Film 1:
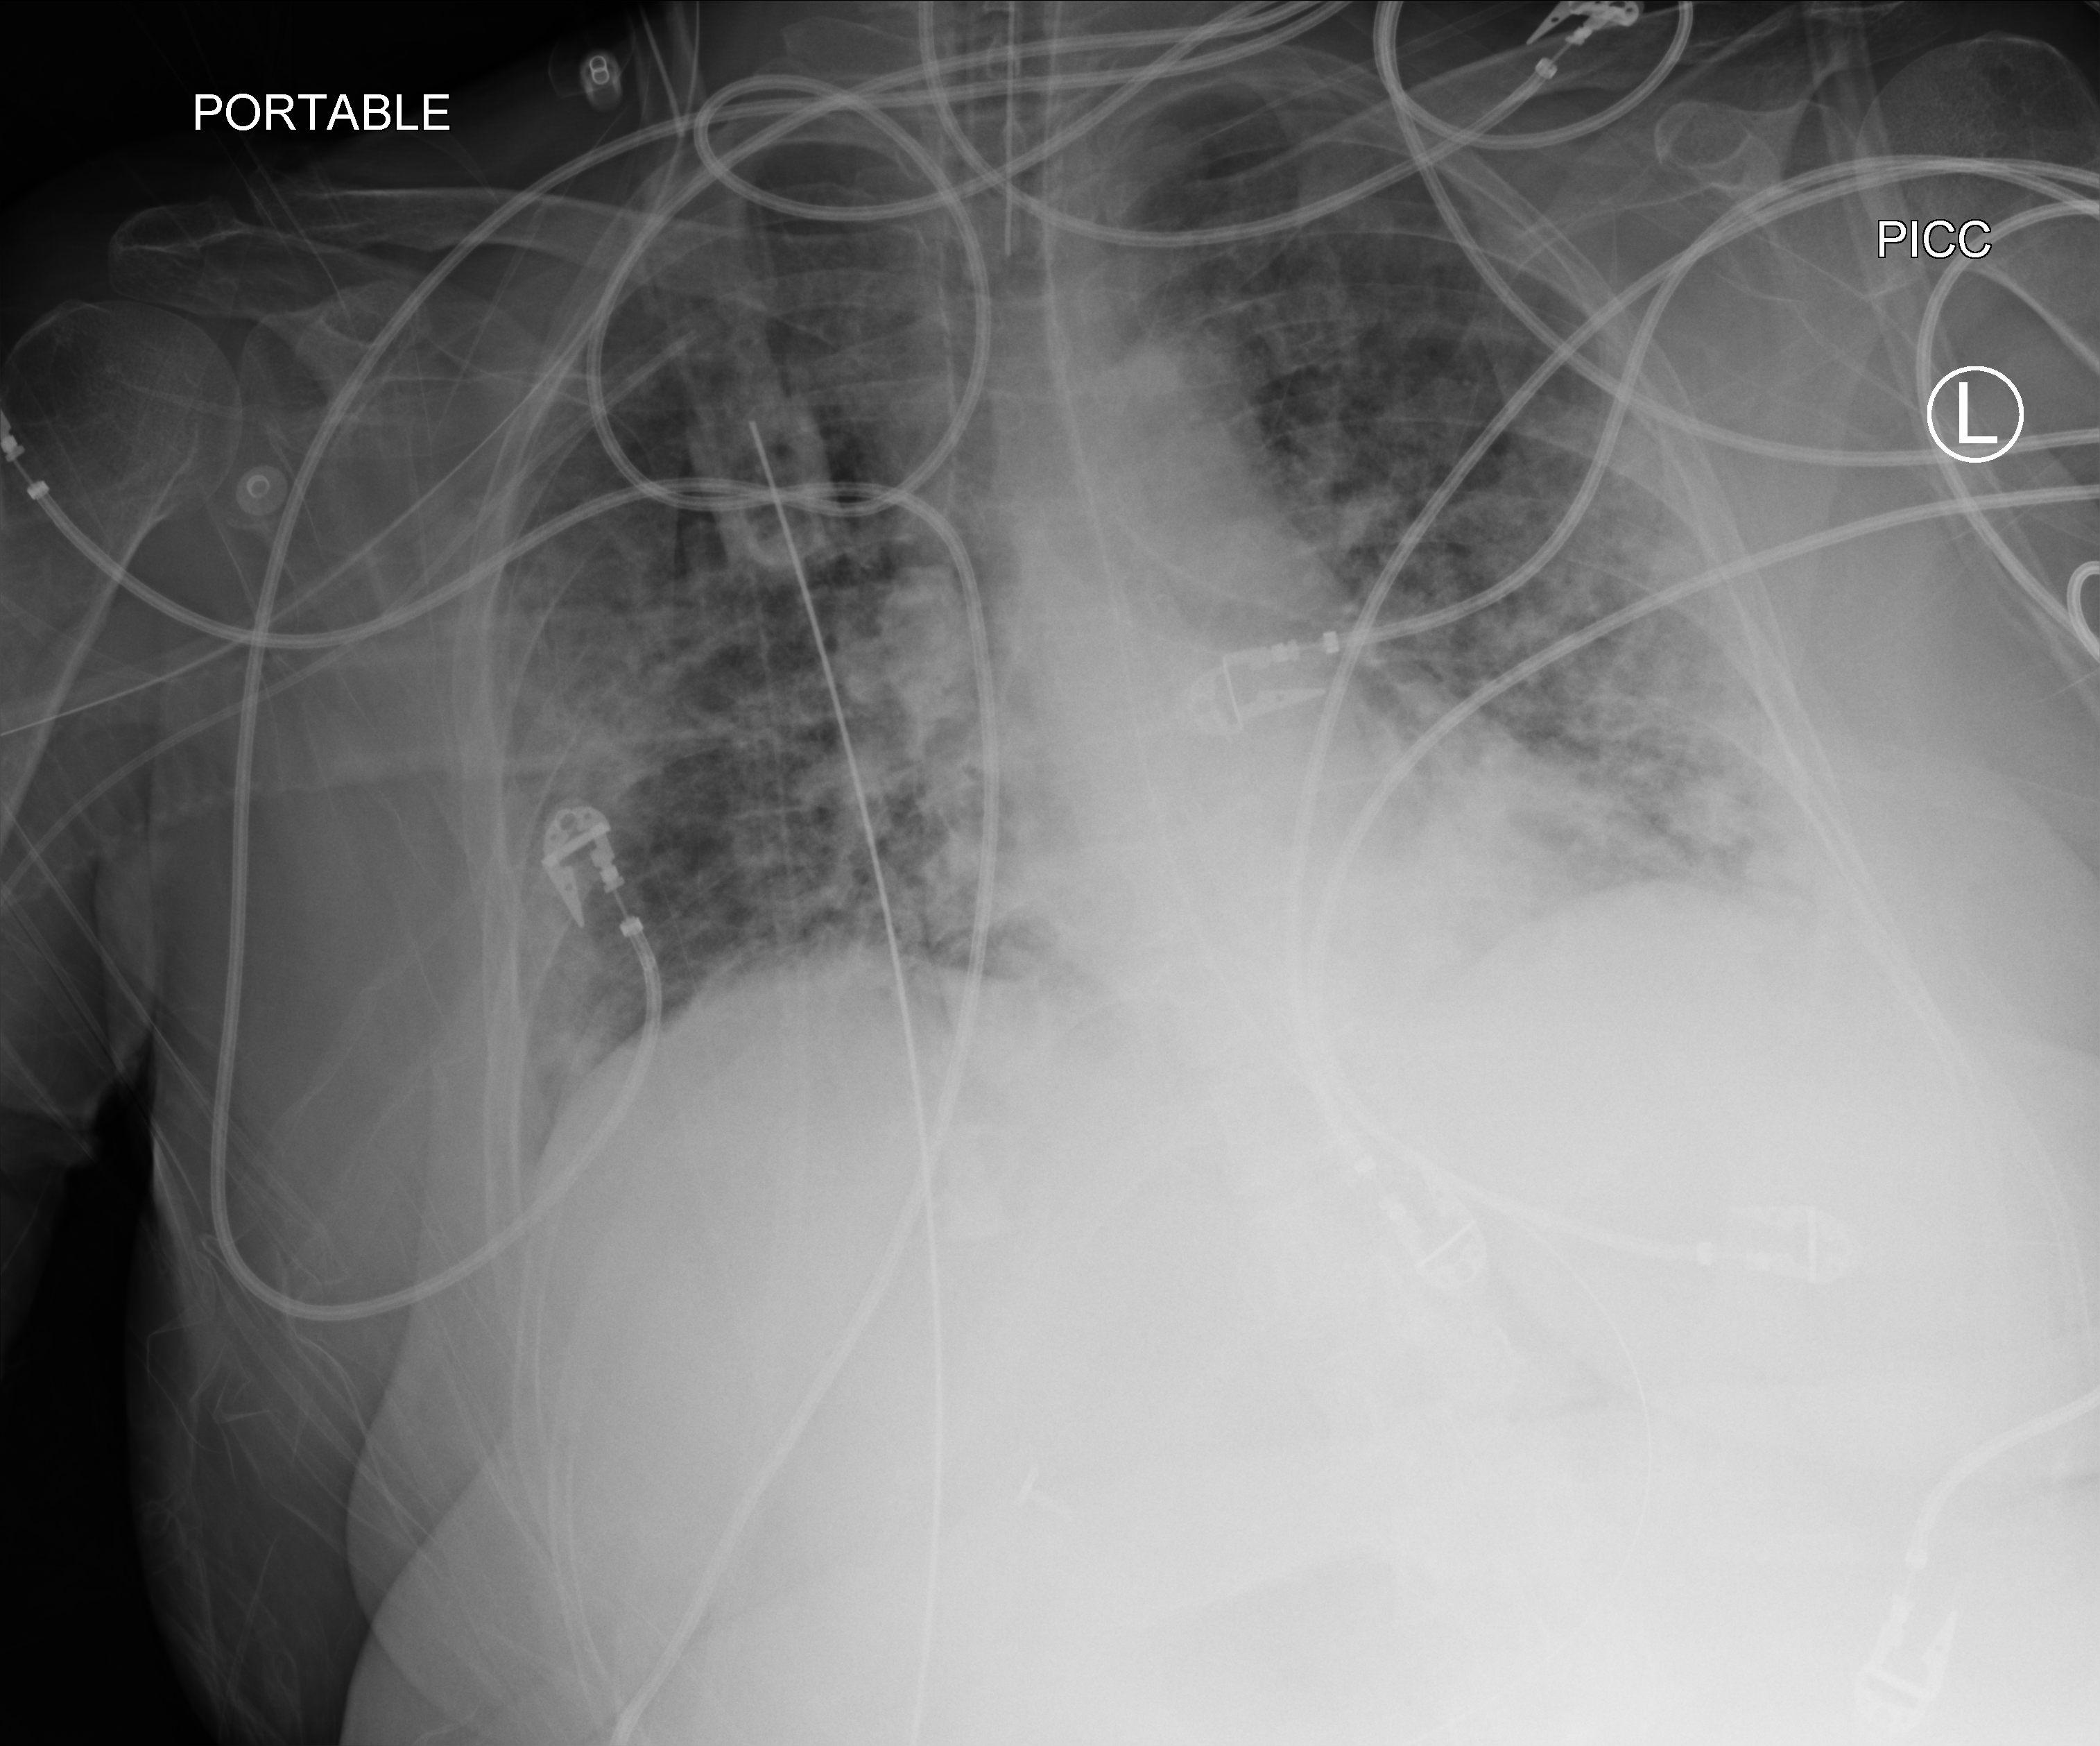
Frontal chest film.
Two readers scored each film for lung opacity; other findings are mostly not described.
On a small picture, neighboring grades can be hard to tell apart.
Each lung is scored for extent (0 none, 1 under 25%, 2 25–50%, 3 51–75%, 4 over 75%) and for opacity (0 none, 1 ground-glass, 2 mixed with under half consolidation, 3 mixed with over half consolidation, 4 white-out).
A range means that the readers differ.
Right lung extent 3–4, opacity 2–3; left lung extent 3–4, opacity 2–3. Mean totals: extent 7 of 8, opacity 5 of 8.
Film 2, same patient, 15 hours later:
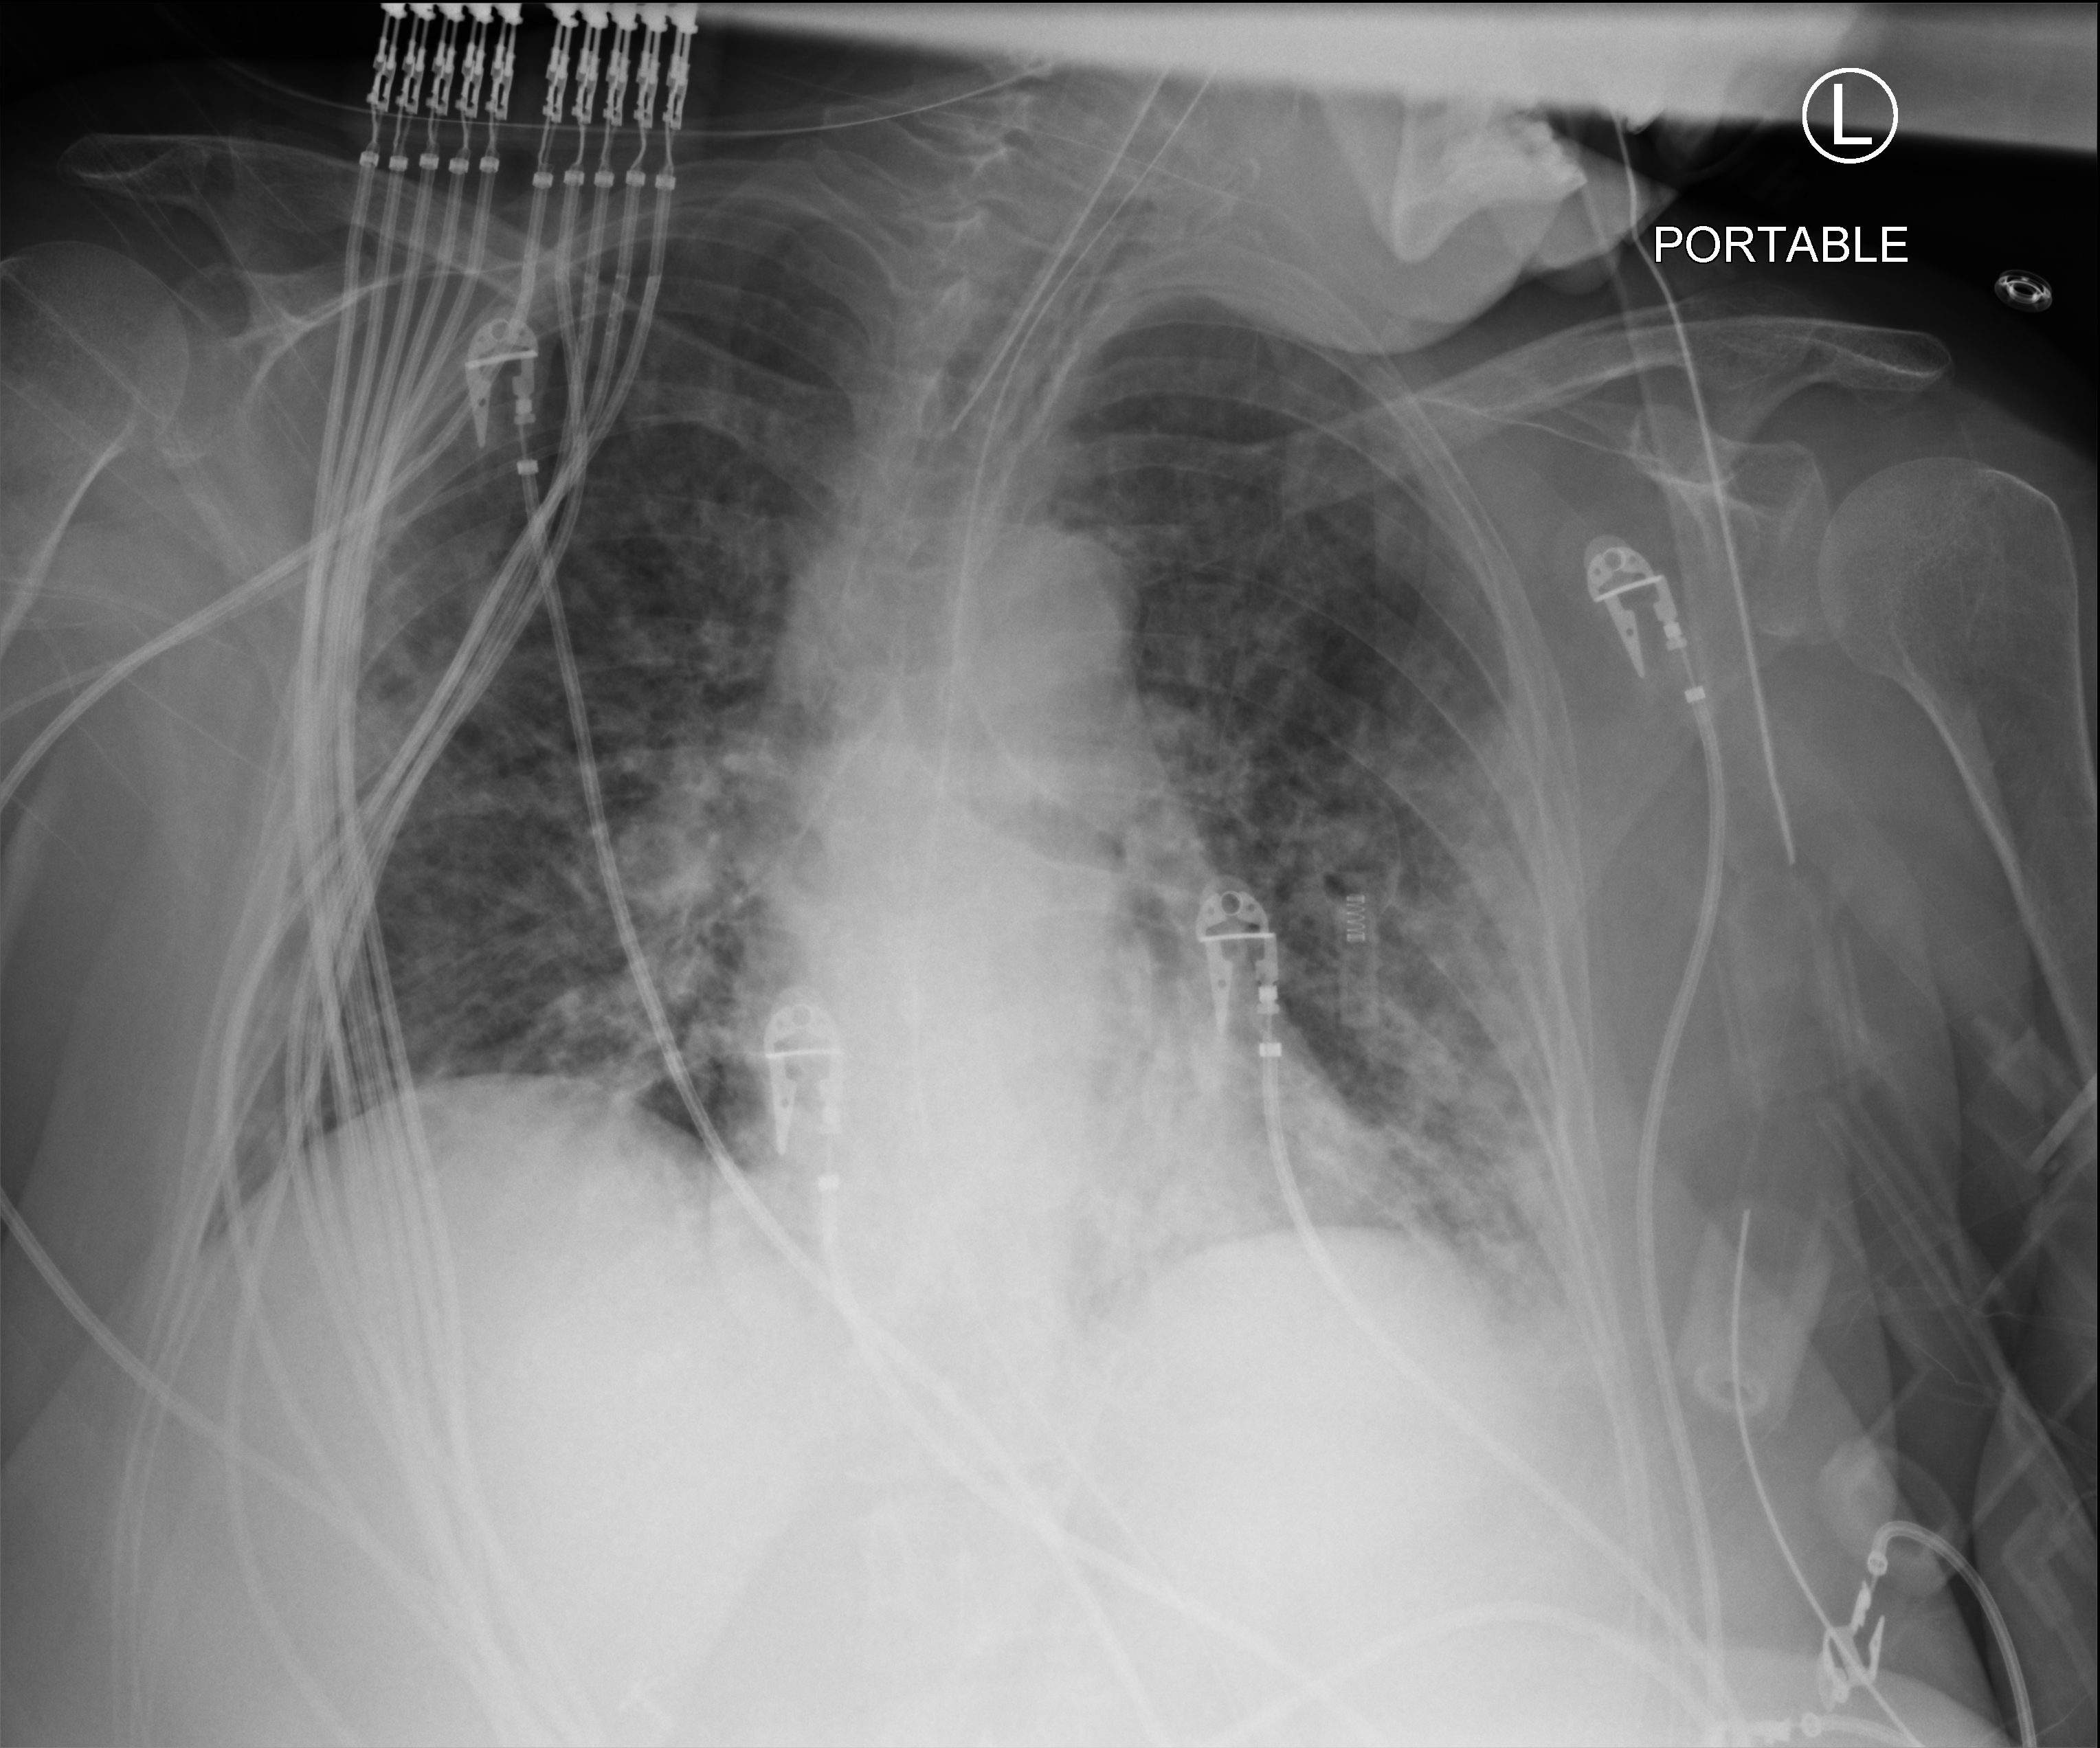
Right lung extent 3–4, opacity 2; left lung extent 3–4, opacity 2–3. Mean totals: extent 7 of 8, opacity 4.5 of 8.
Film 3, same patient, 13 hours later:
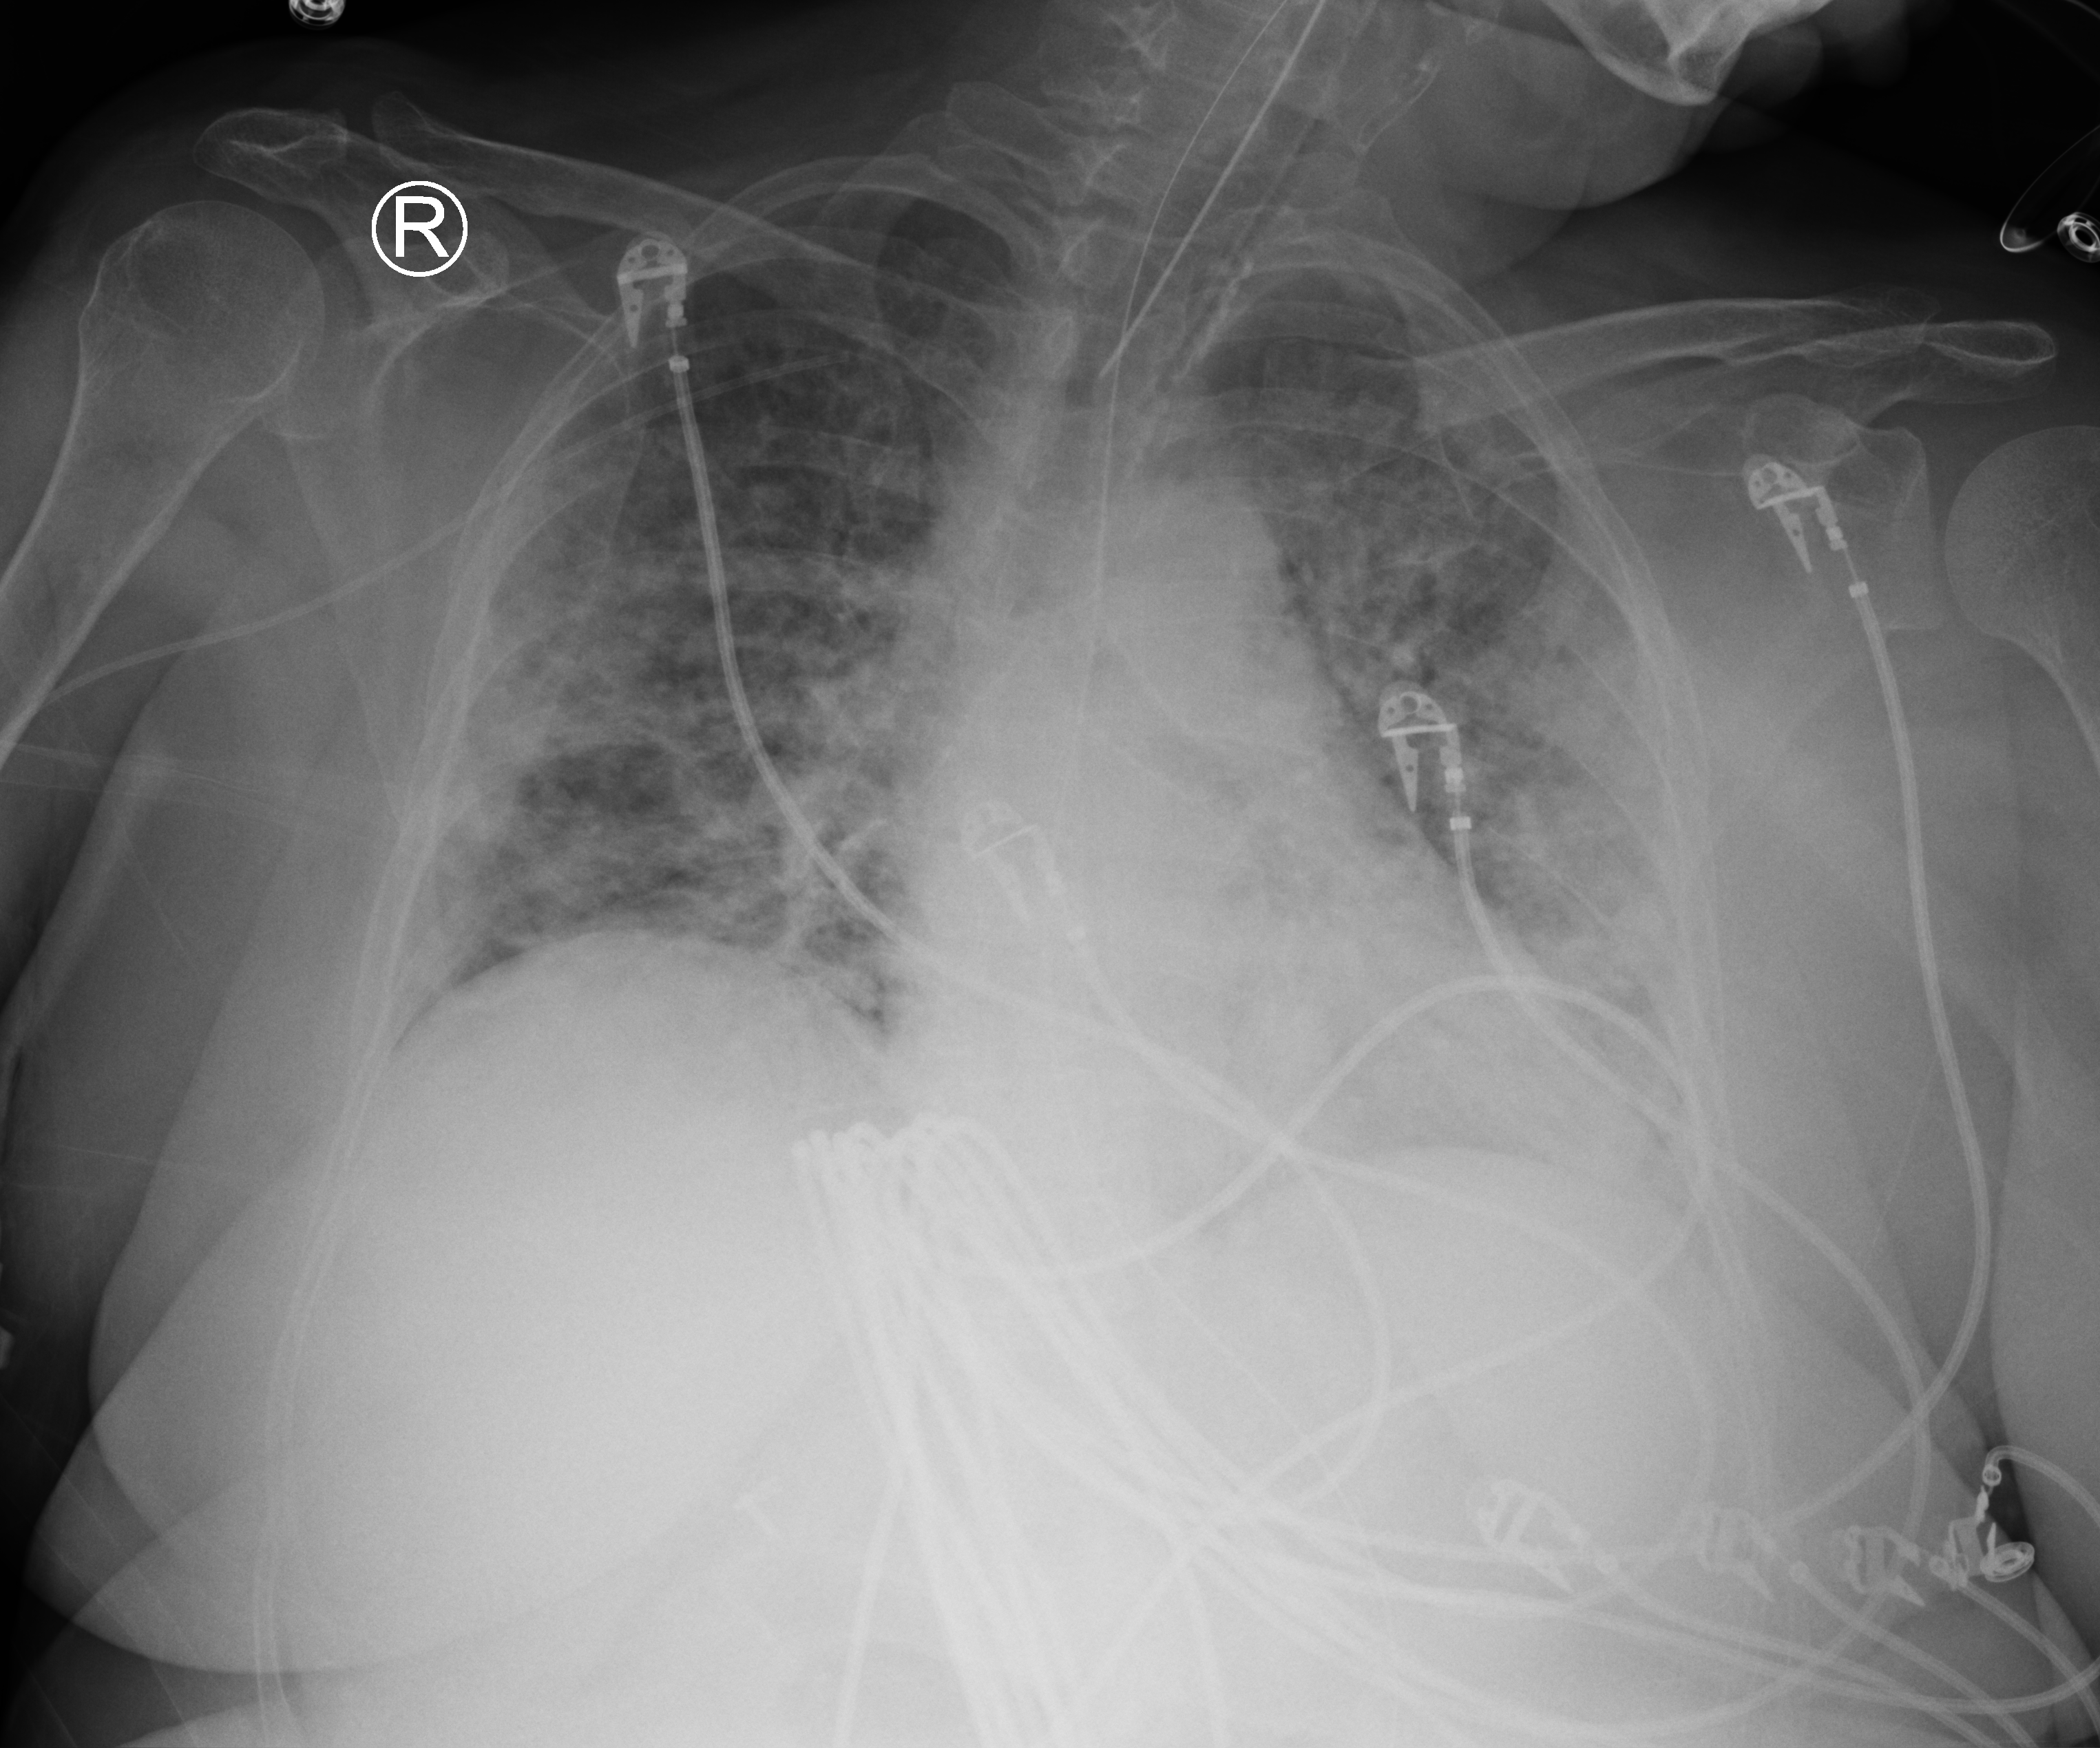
Right lung extent 3–4, opacity 2–3; left lung extent 3–4, opacity 3. Mean totals: extent 7 of 8, opacity 5.5 of 8.
The first and last films have the same mean total extent, 7 of 8.